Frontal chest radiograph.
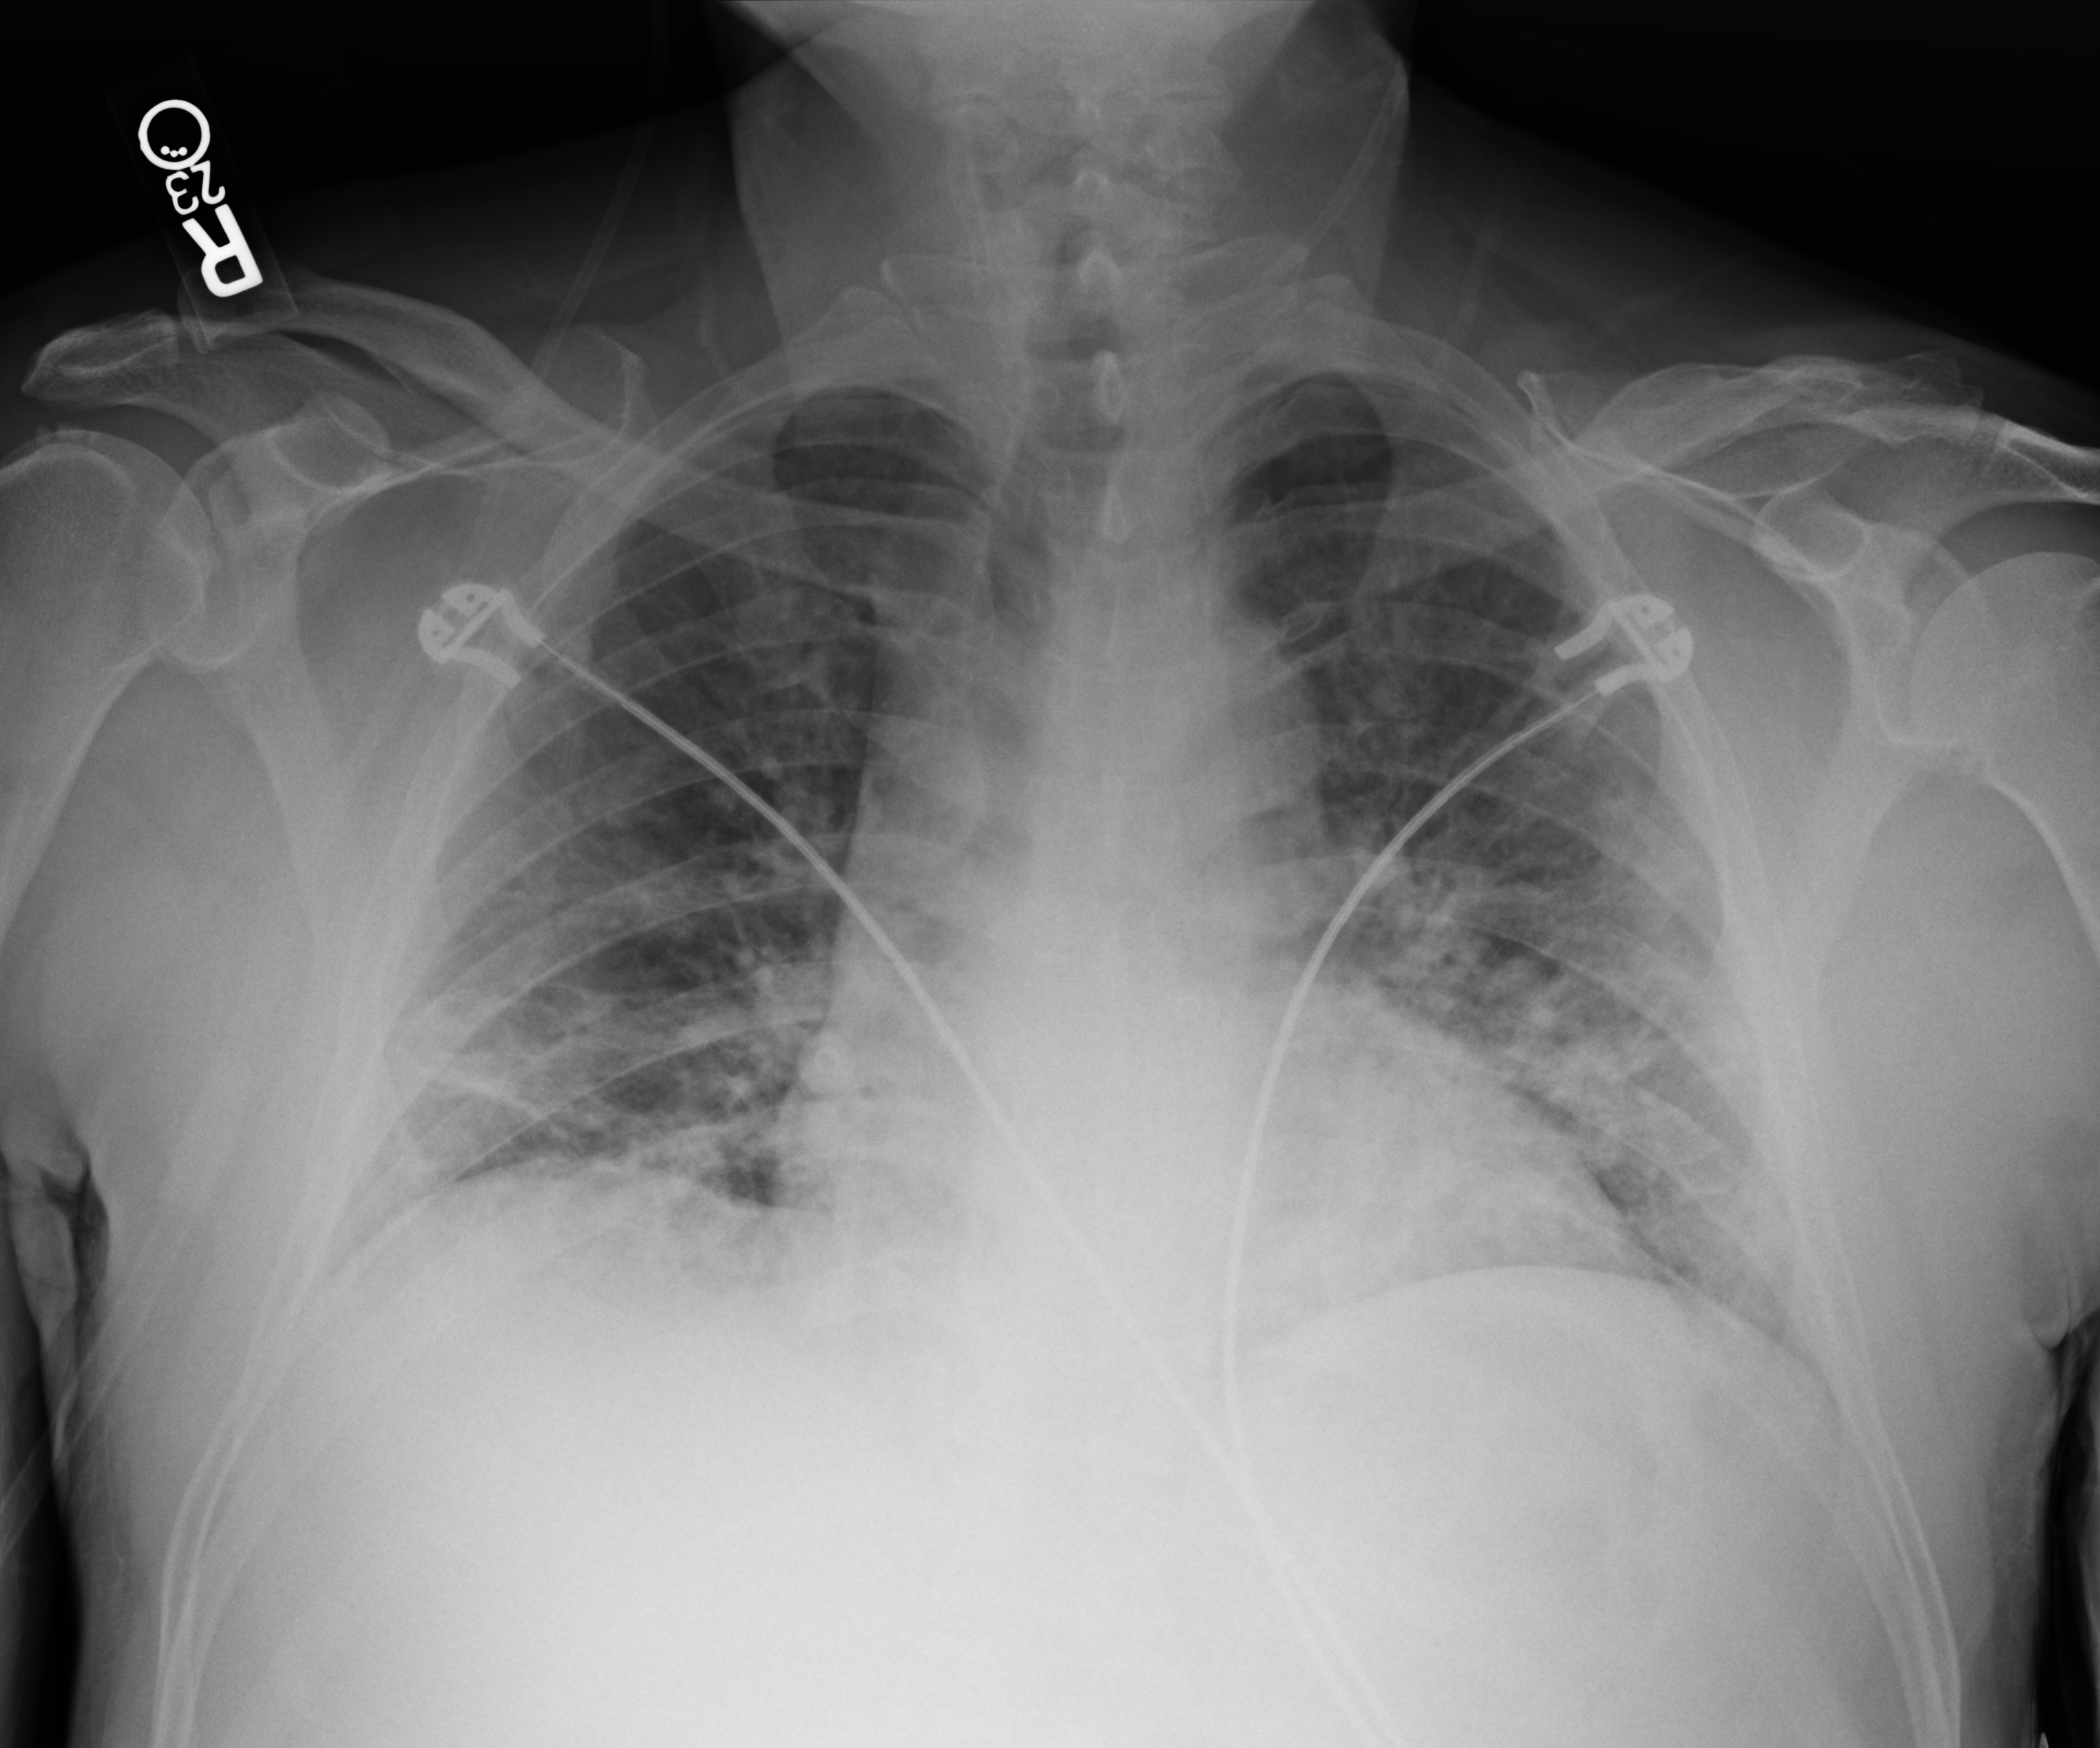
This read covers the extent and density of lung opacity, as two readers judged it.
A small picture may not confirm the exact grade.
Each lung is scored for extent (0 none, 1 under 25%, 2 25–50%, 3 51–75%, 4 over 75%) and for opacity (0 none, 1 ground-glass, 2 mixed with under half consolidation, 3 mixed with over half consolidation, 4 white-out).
{"reads": [{"right_extent": 1, "right_opacity": 2, "left_extent": 2, "left_opacity": 2}, {"right_extent": 2, "right_opacity": 2, "left_extent": 3, "left_opacity": 3}]}